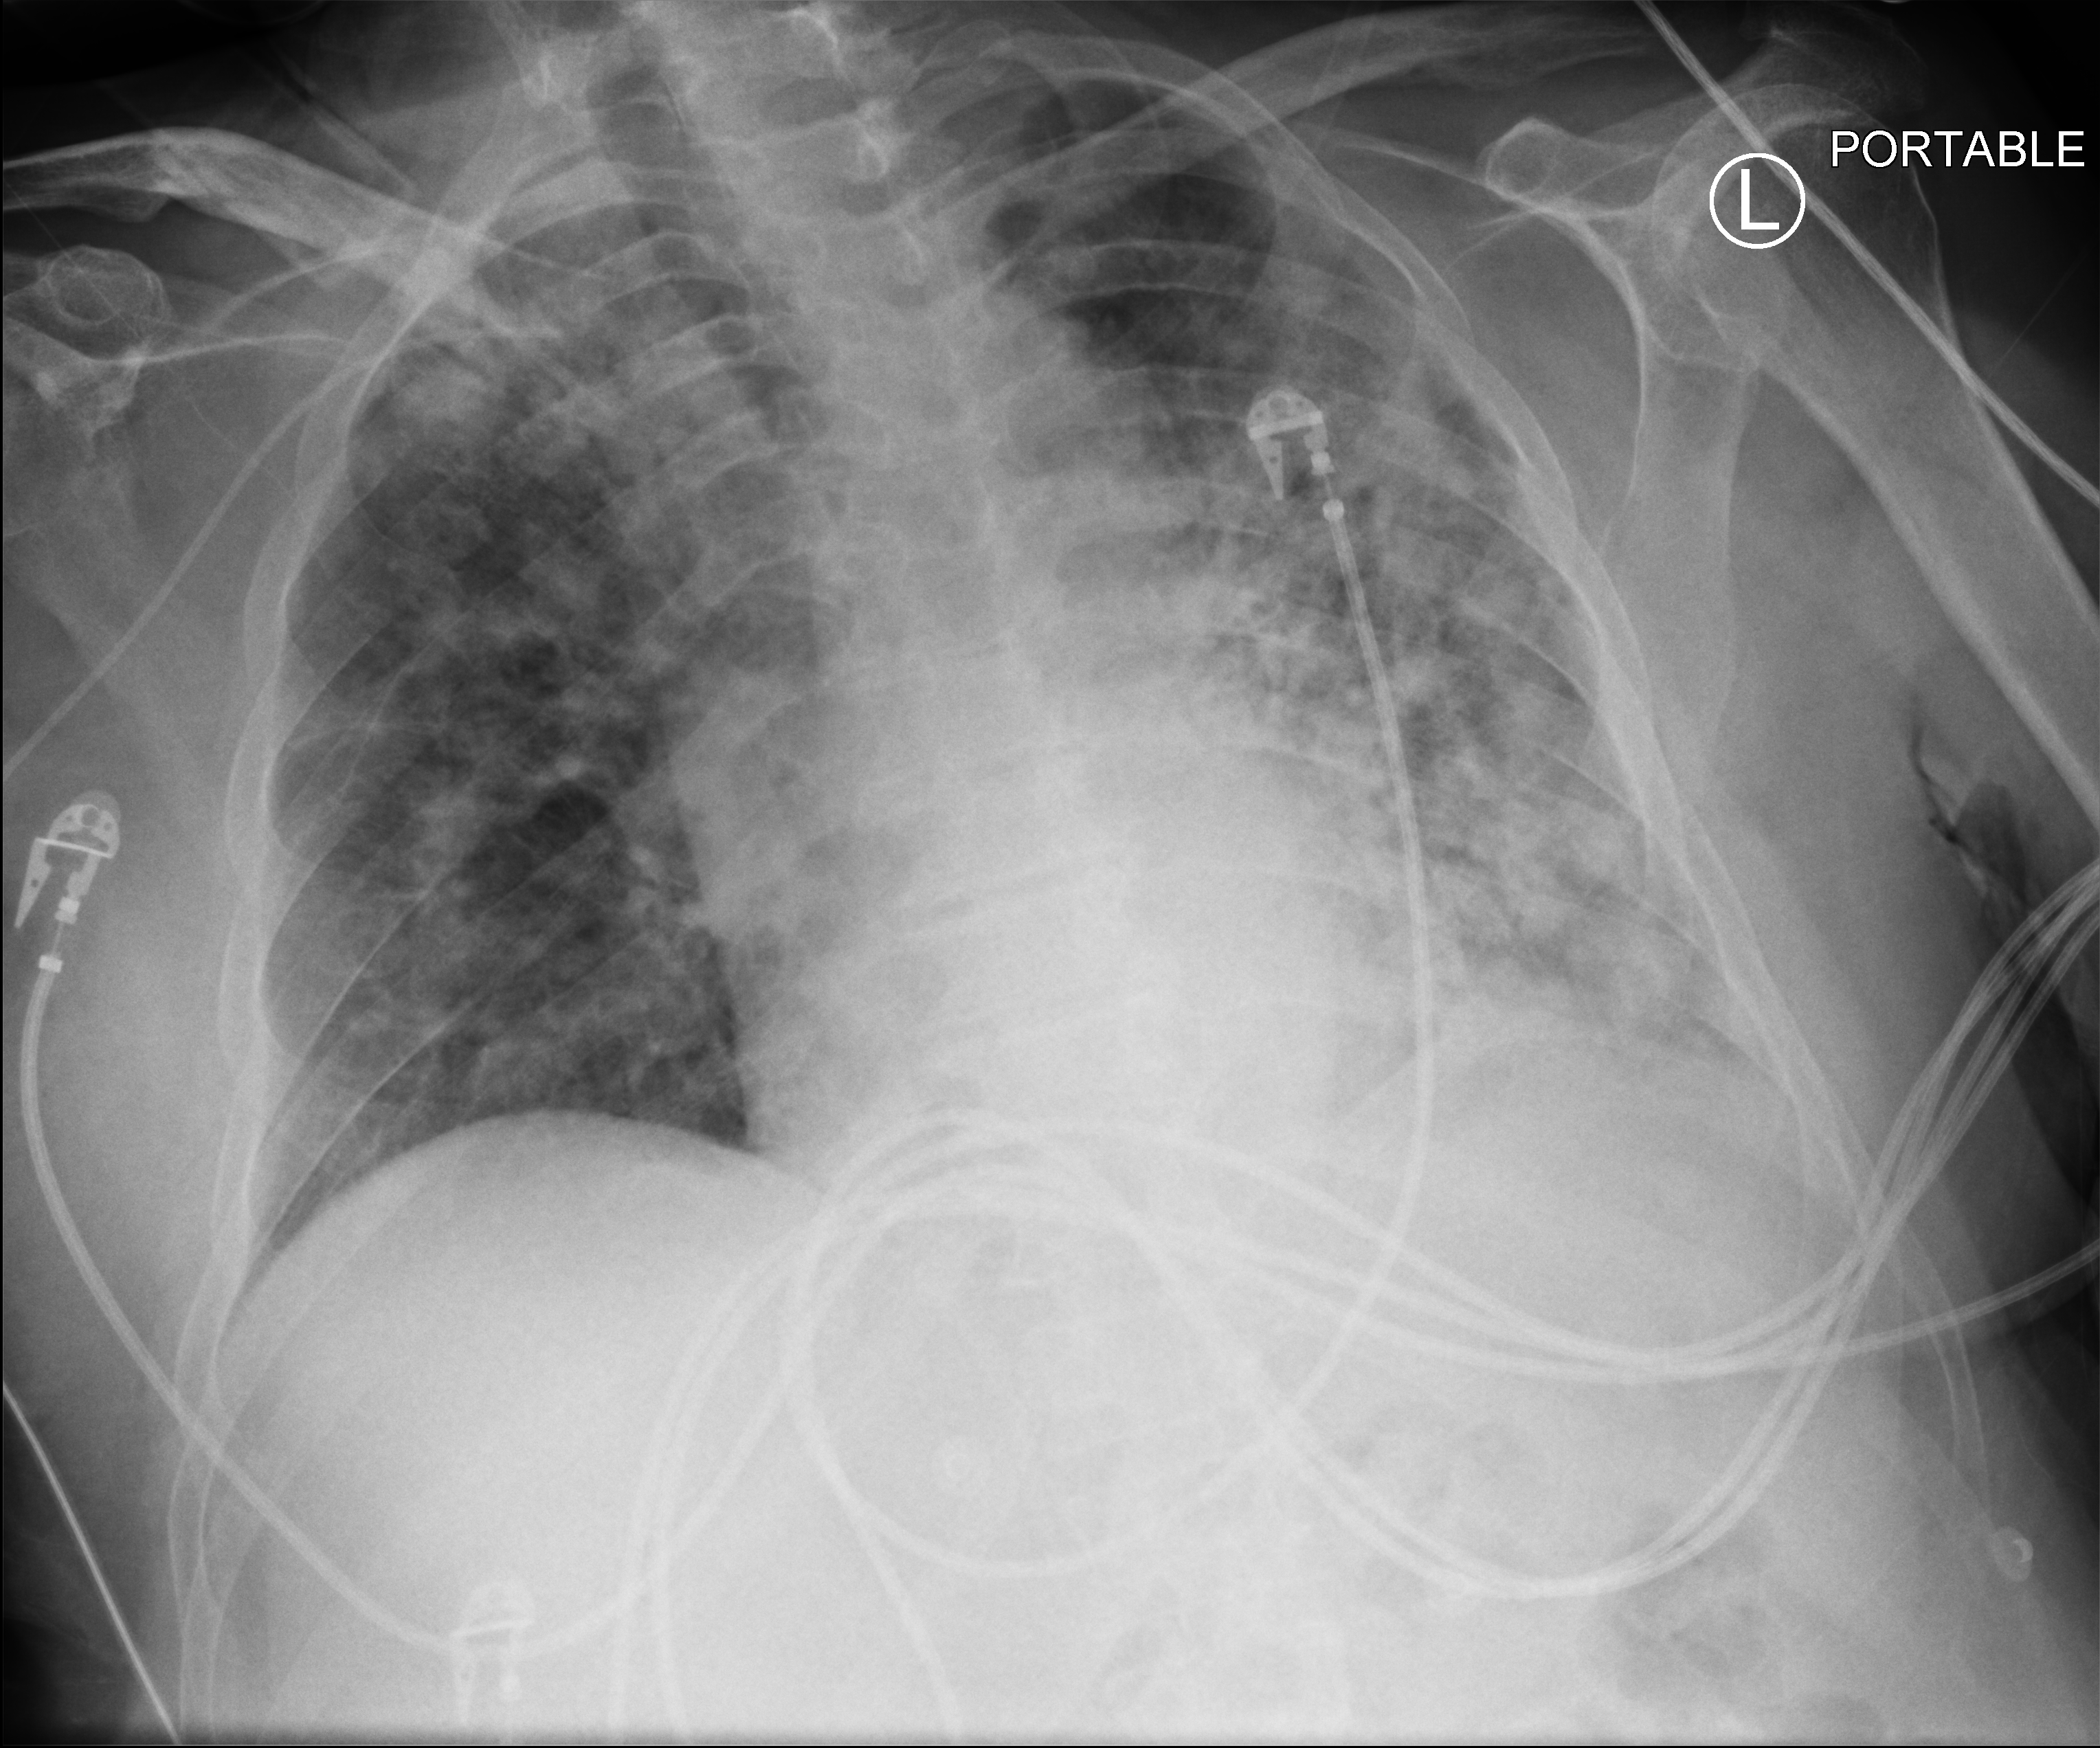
Frontal chest radiograph.
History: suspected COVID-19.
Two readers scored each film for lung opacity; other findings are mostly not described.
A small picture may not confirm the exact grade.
Right lung: one reader saw mixed opacity, mostly ground-glass, involving over 75%; the other saw mixed opacity, mostly consolidation, involving over 75%. Left lung: mixed opacity, mostly consolidation, involving over 75%.